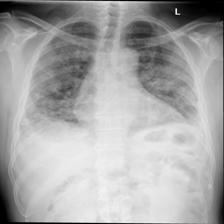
Frontal chest film.
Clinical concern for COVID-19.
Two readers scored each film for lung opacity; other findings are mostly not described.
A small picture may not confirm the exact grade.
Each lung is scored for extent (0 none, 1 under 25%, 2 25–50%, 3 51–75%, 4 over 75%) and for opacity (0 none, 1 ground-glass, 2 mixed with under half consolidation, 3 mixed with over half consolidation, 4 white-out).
{"reads": [{"right_extent": 4, "right_opacity": 2, "left_extent": 3, "left_opacity": 2}, {"right_extent": 3, "right_opacity": 2, "left_extent": 3, "left_opacity": 2}]}